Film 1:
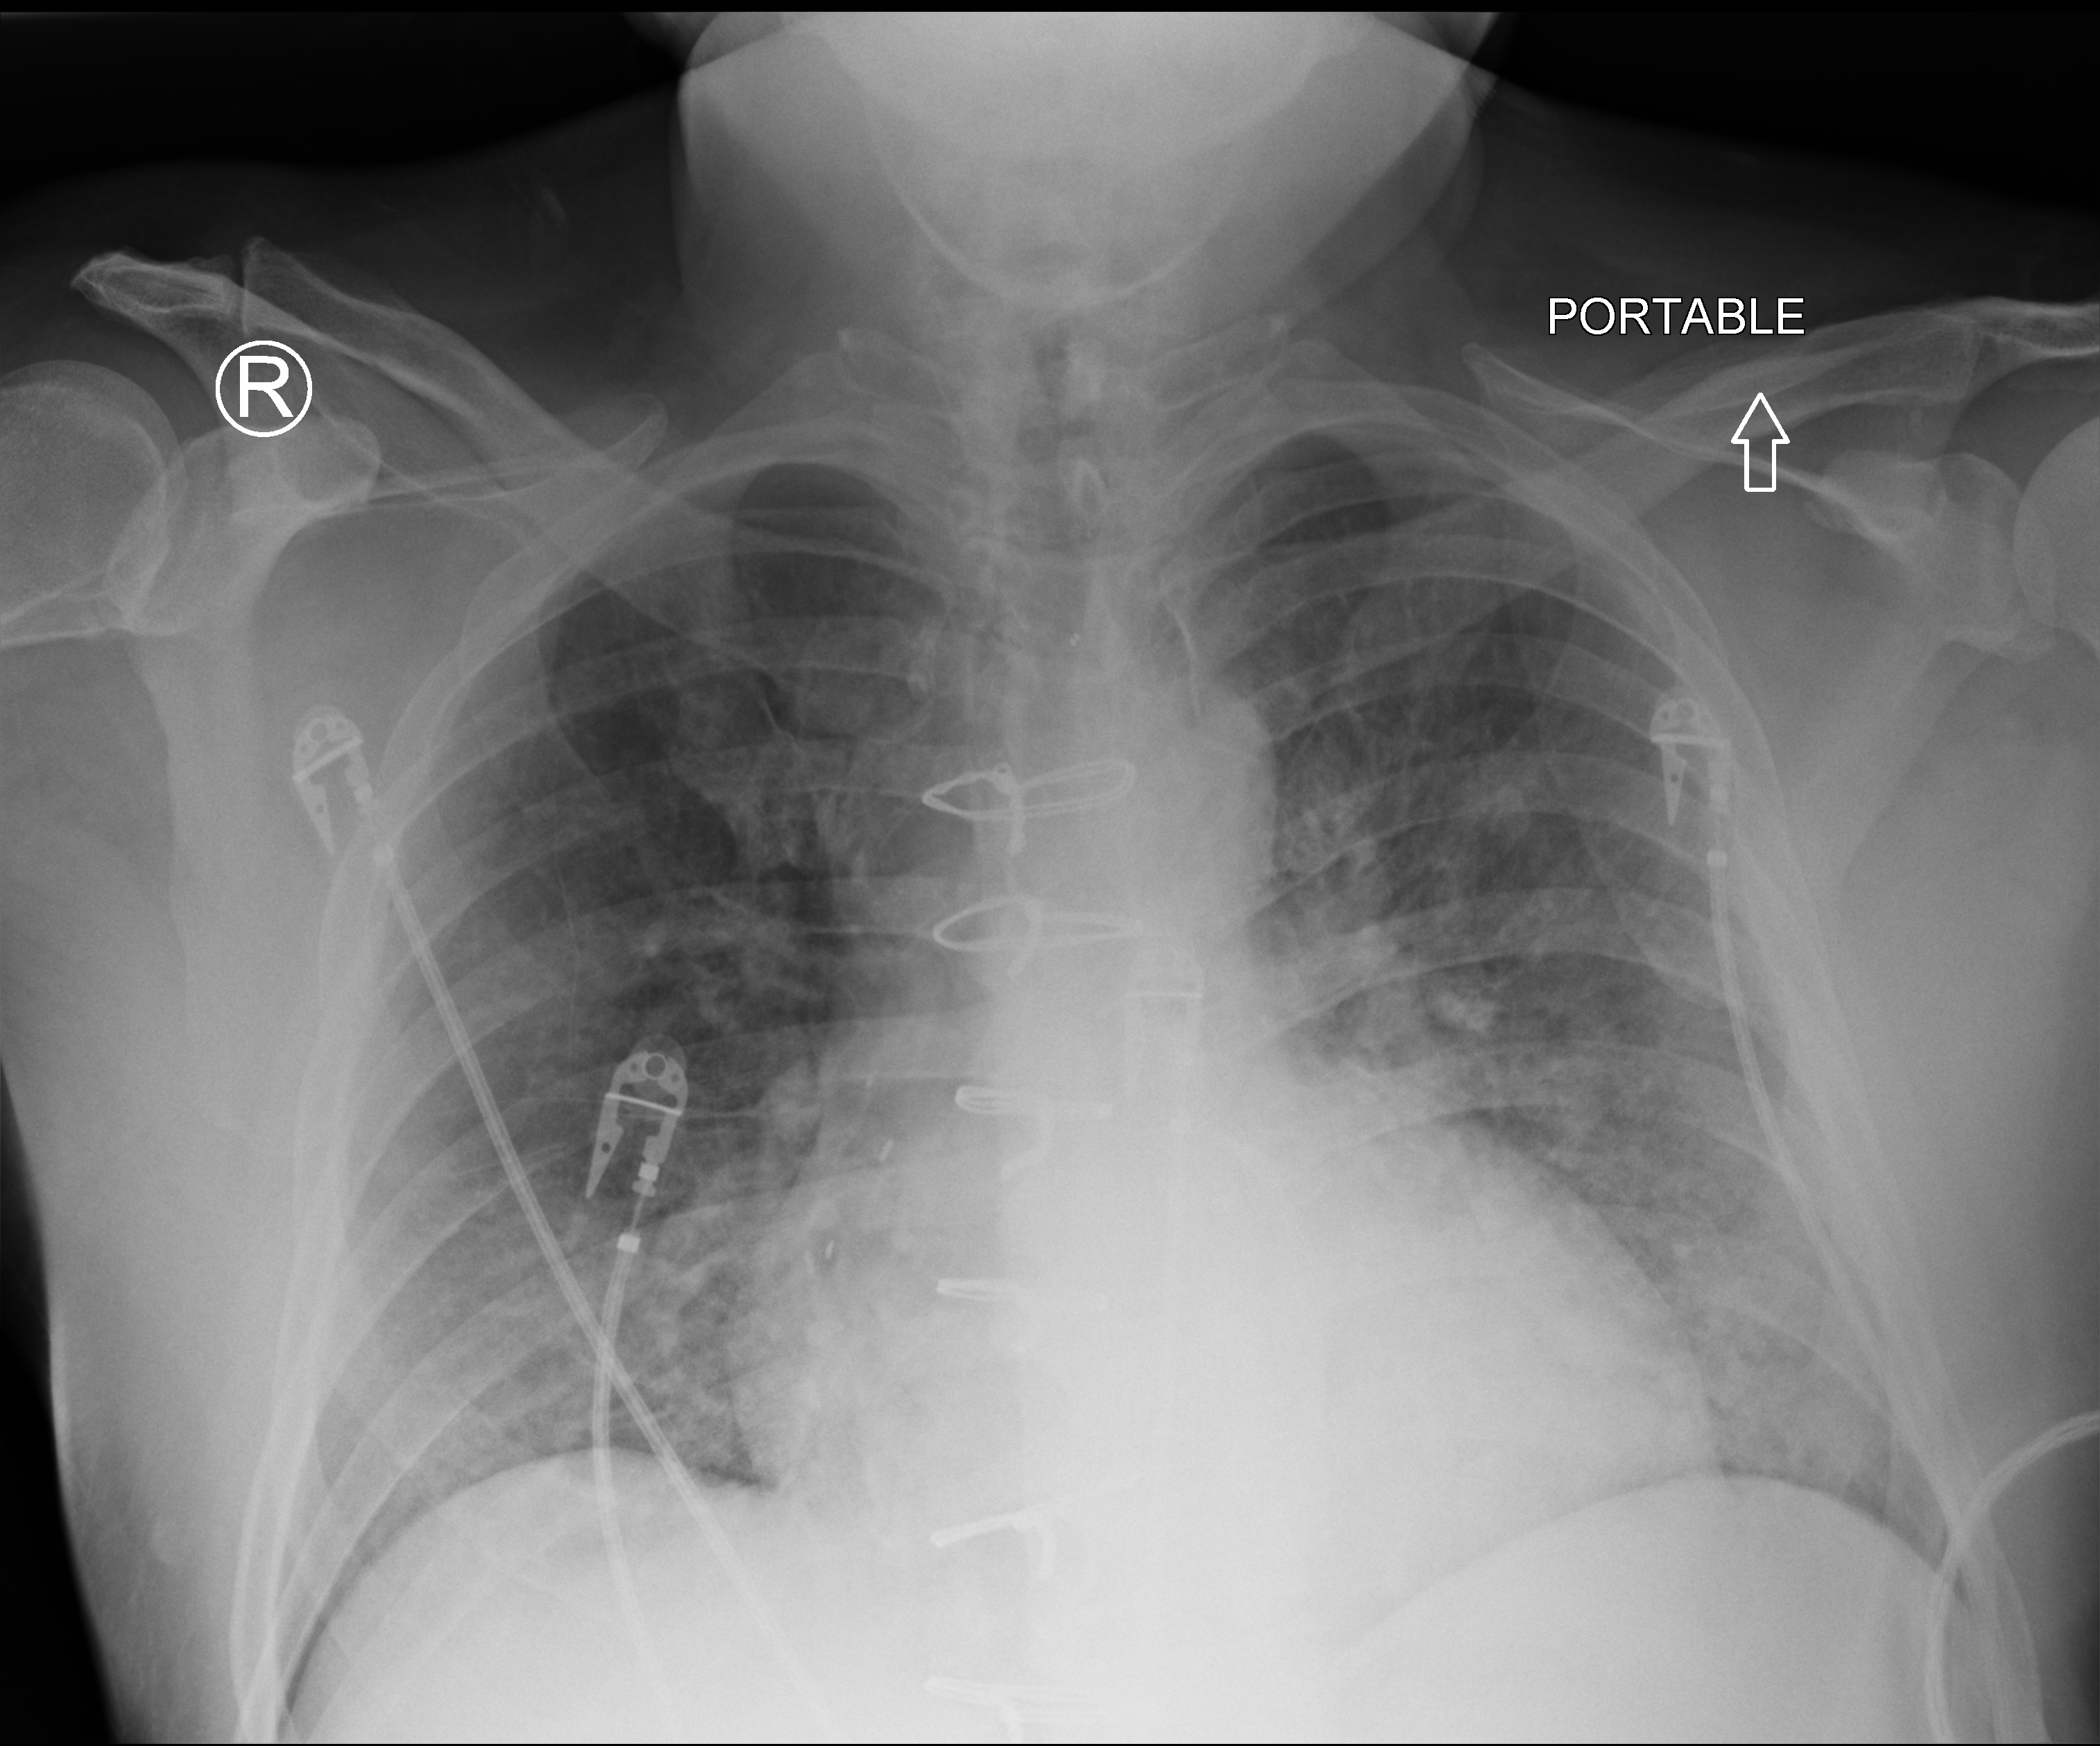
Frontal chest radiograph.
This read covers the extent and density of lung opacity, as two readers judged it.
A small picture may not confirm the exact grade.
Right lung: ground-glass opacity, involving 25–50%. Left lung: ground-glass opacity, involving 25–75% (readers differ).
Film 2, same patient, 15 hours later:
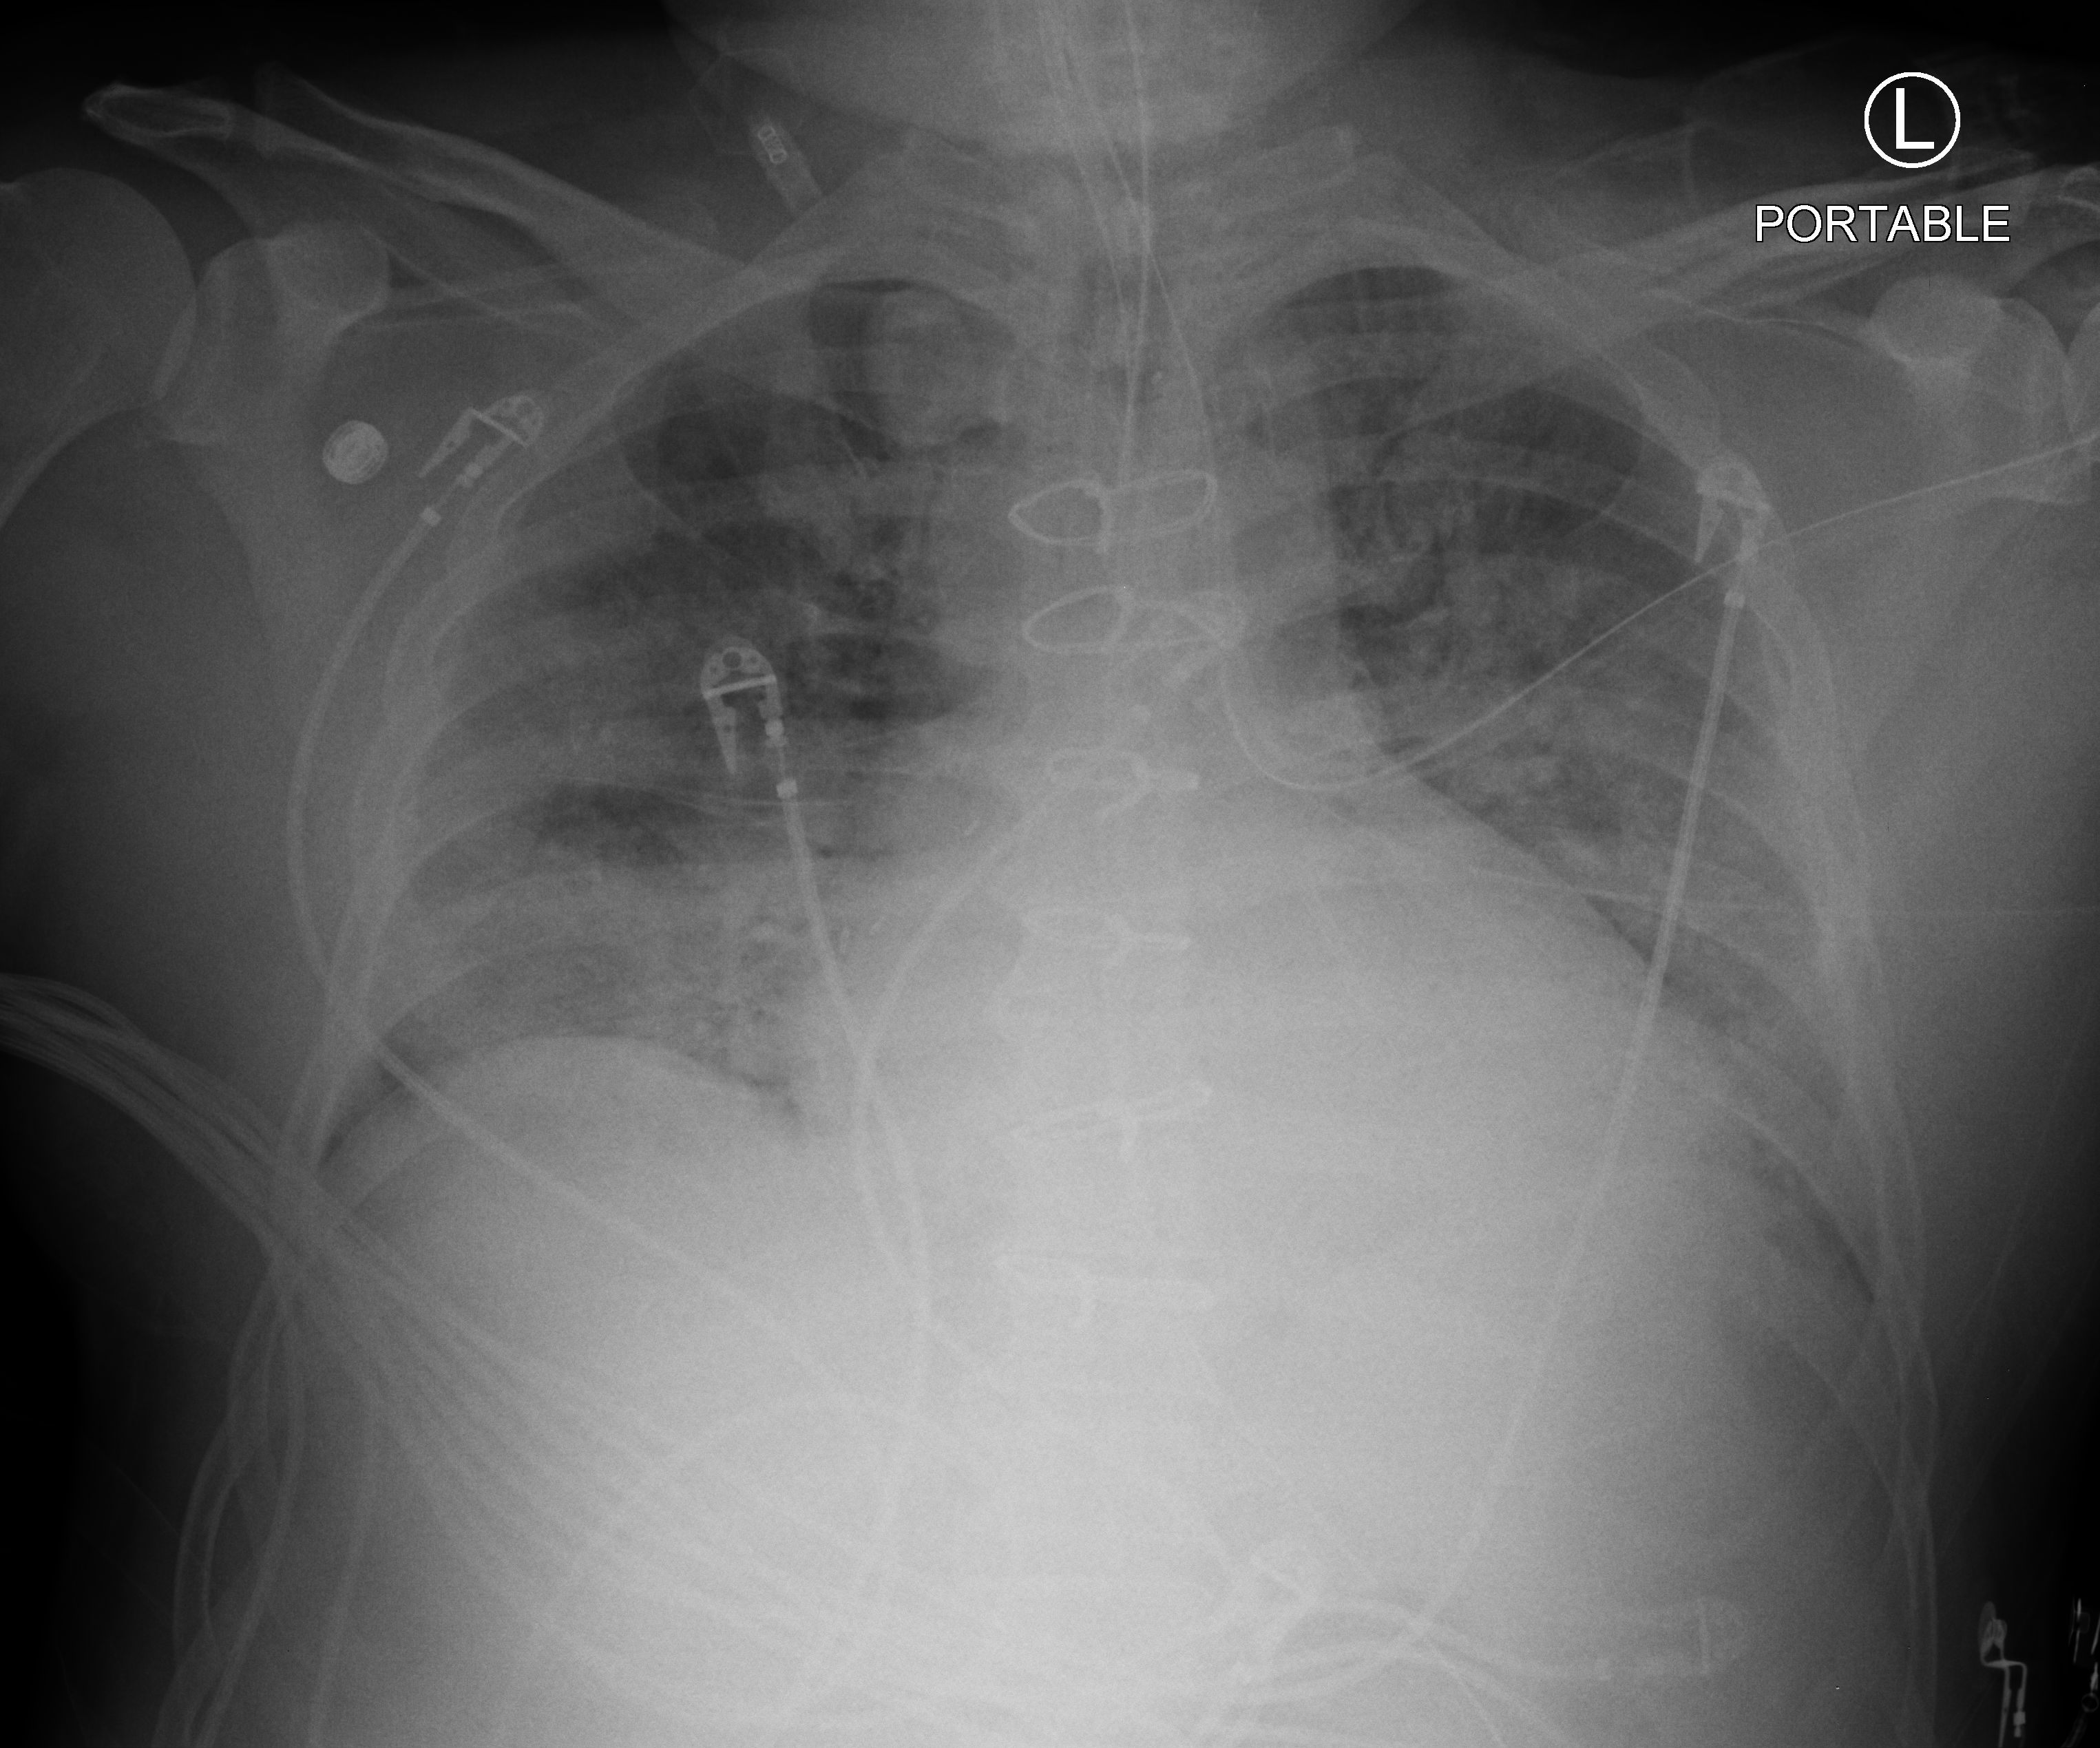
Right lung: ground-glass opacity, involving 51–75%. Left lung: ground-glass opacity, involving 51–75%.
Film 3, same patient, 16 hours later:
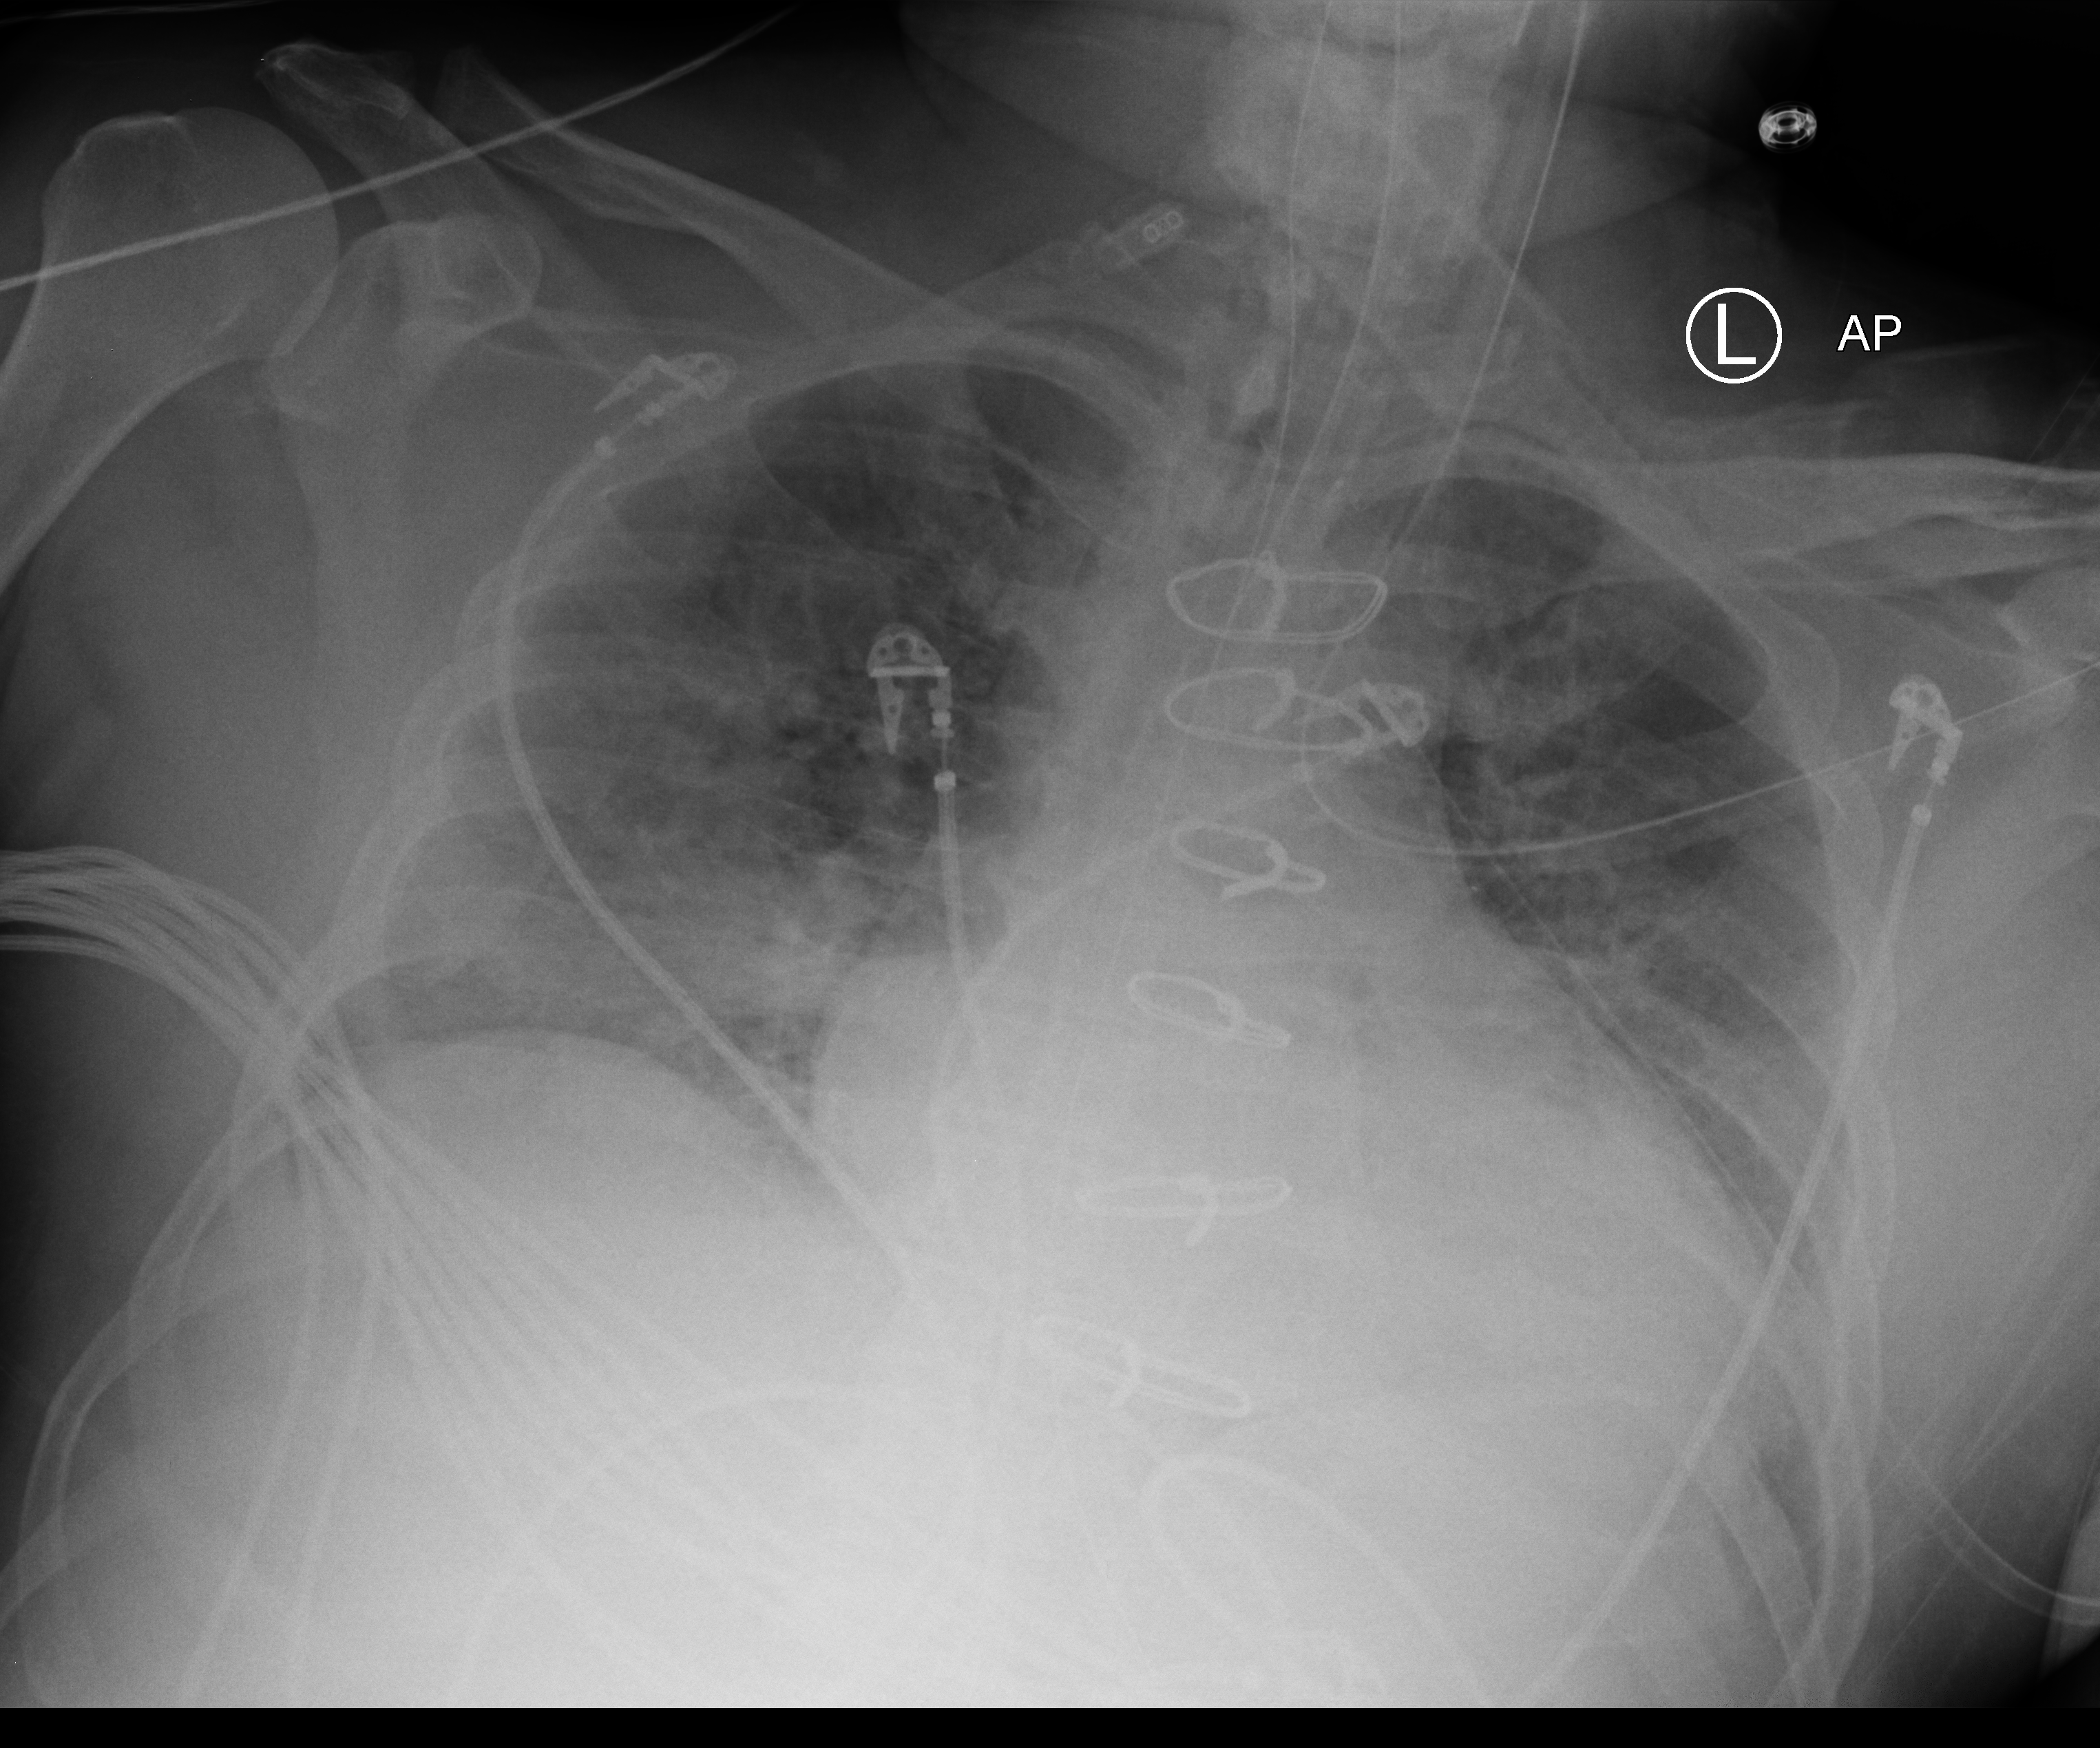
Right lung: ground-glass opacity, involving 51–100% (readers differ). Left lung: ground-glass opacity, involving 51–100% (readers differ).
Mean total extent rose from 4.5 of 8 on the first film to 7 on the last.